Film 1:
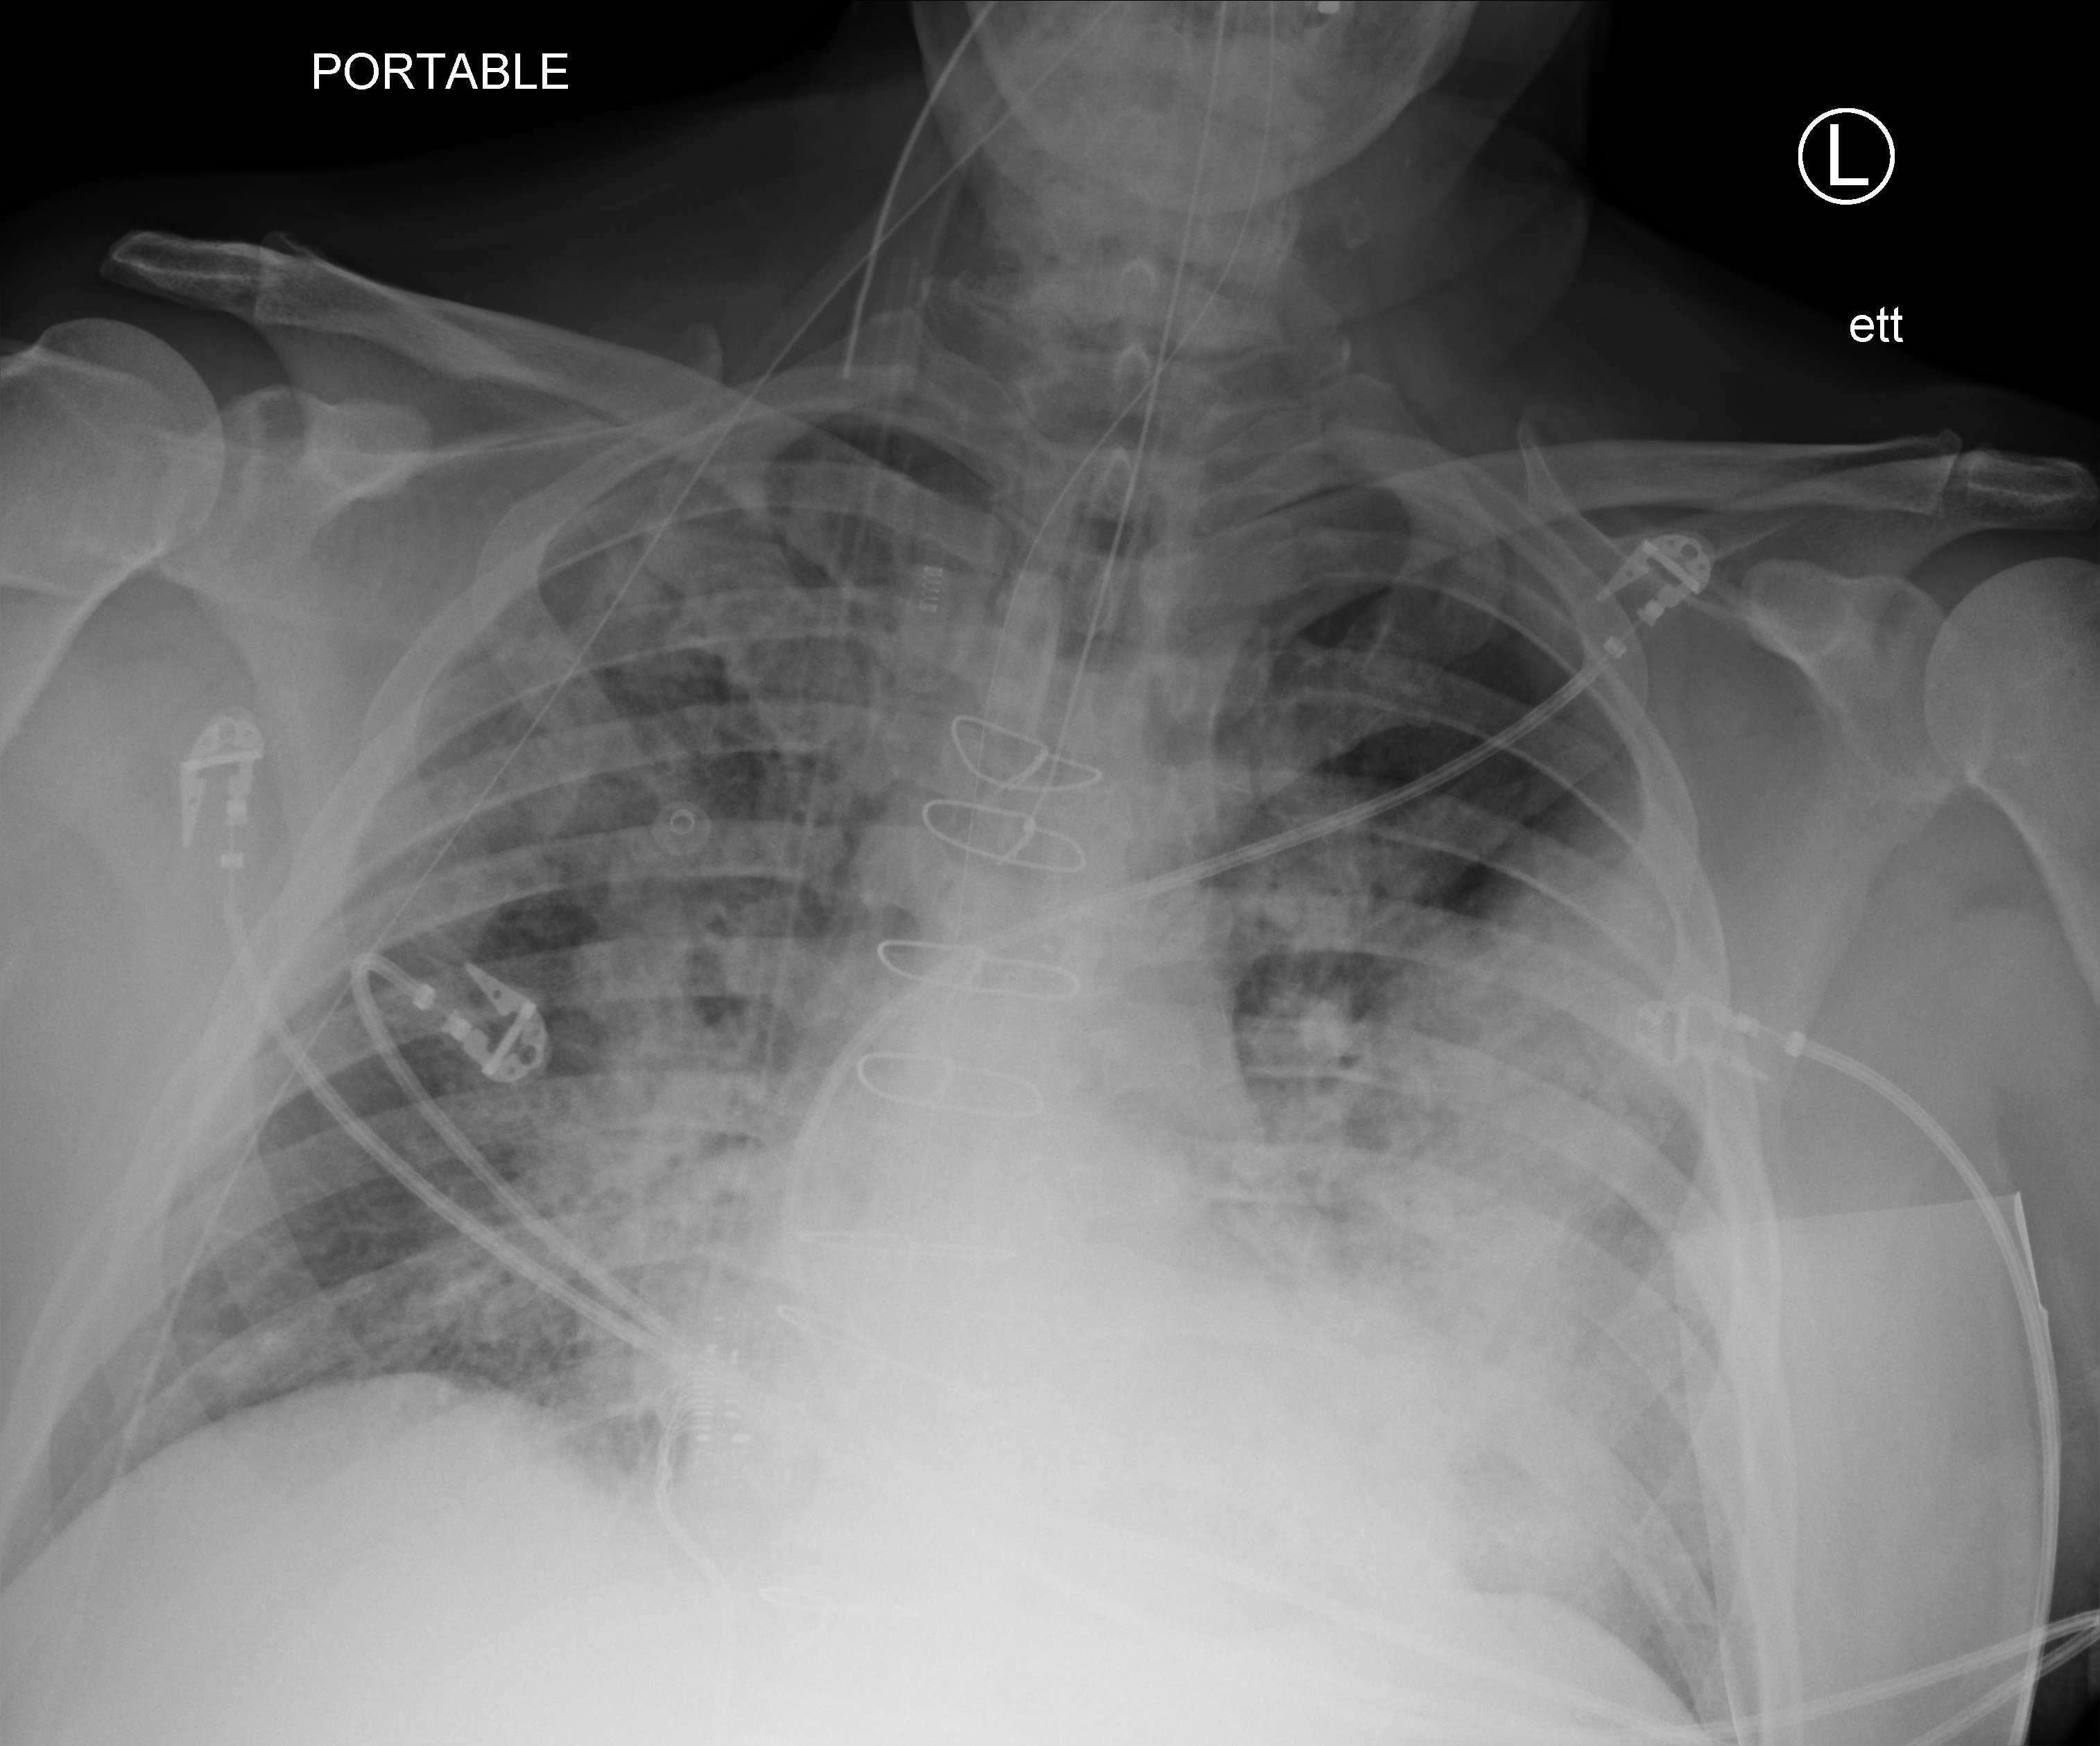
Frontal chest radiograph.
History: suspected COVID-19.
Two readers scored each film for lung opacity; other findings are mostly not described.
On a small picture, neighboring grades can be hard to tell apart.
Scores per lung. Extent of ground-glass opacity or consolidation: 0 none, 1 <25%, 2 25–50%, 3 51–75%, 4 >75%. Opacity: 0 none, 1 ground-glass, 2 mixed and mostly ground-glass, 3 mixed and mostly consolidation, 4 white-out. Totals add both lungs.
{"reads": [{"right_extent": 4, "right_opacity": 2, "left_extent": 4, "left_opacity": 3}, {"right_extent": 4, "right_opacity": 2, "left_extent": 3, "left_opacity": 3}]}
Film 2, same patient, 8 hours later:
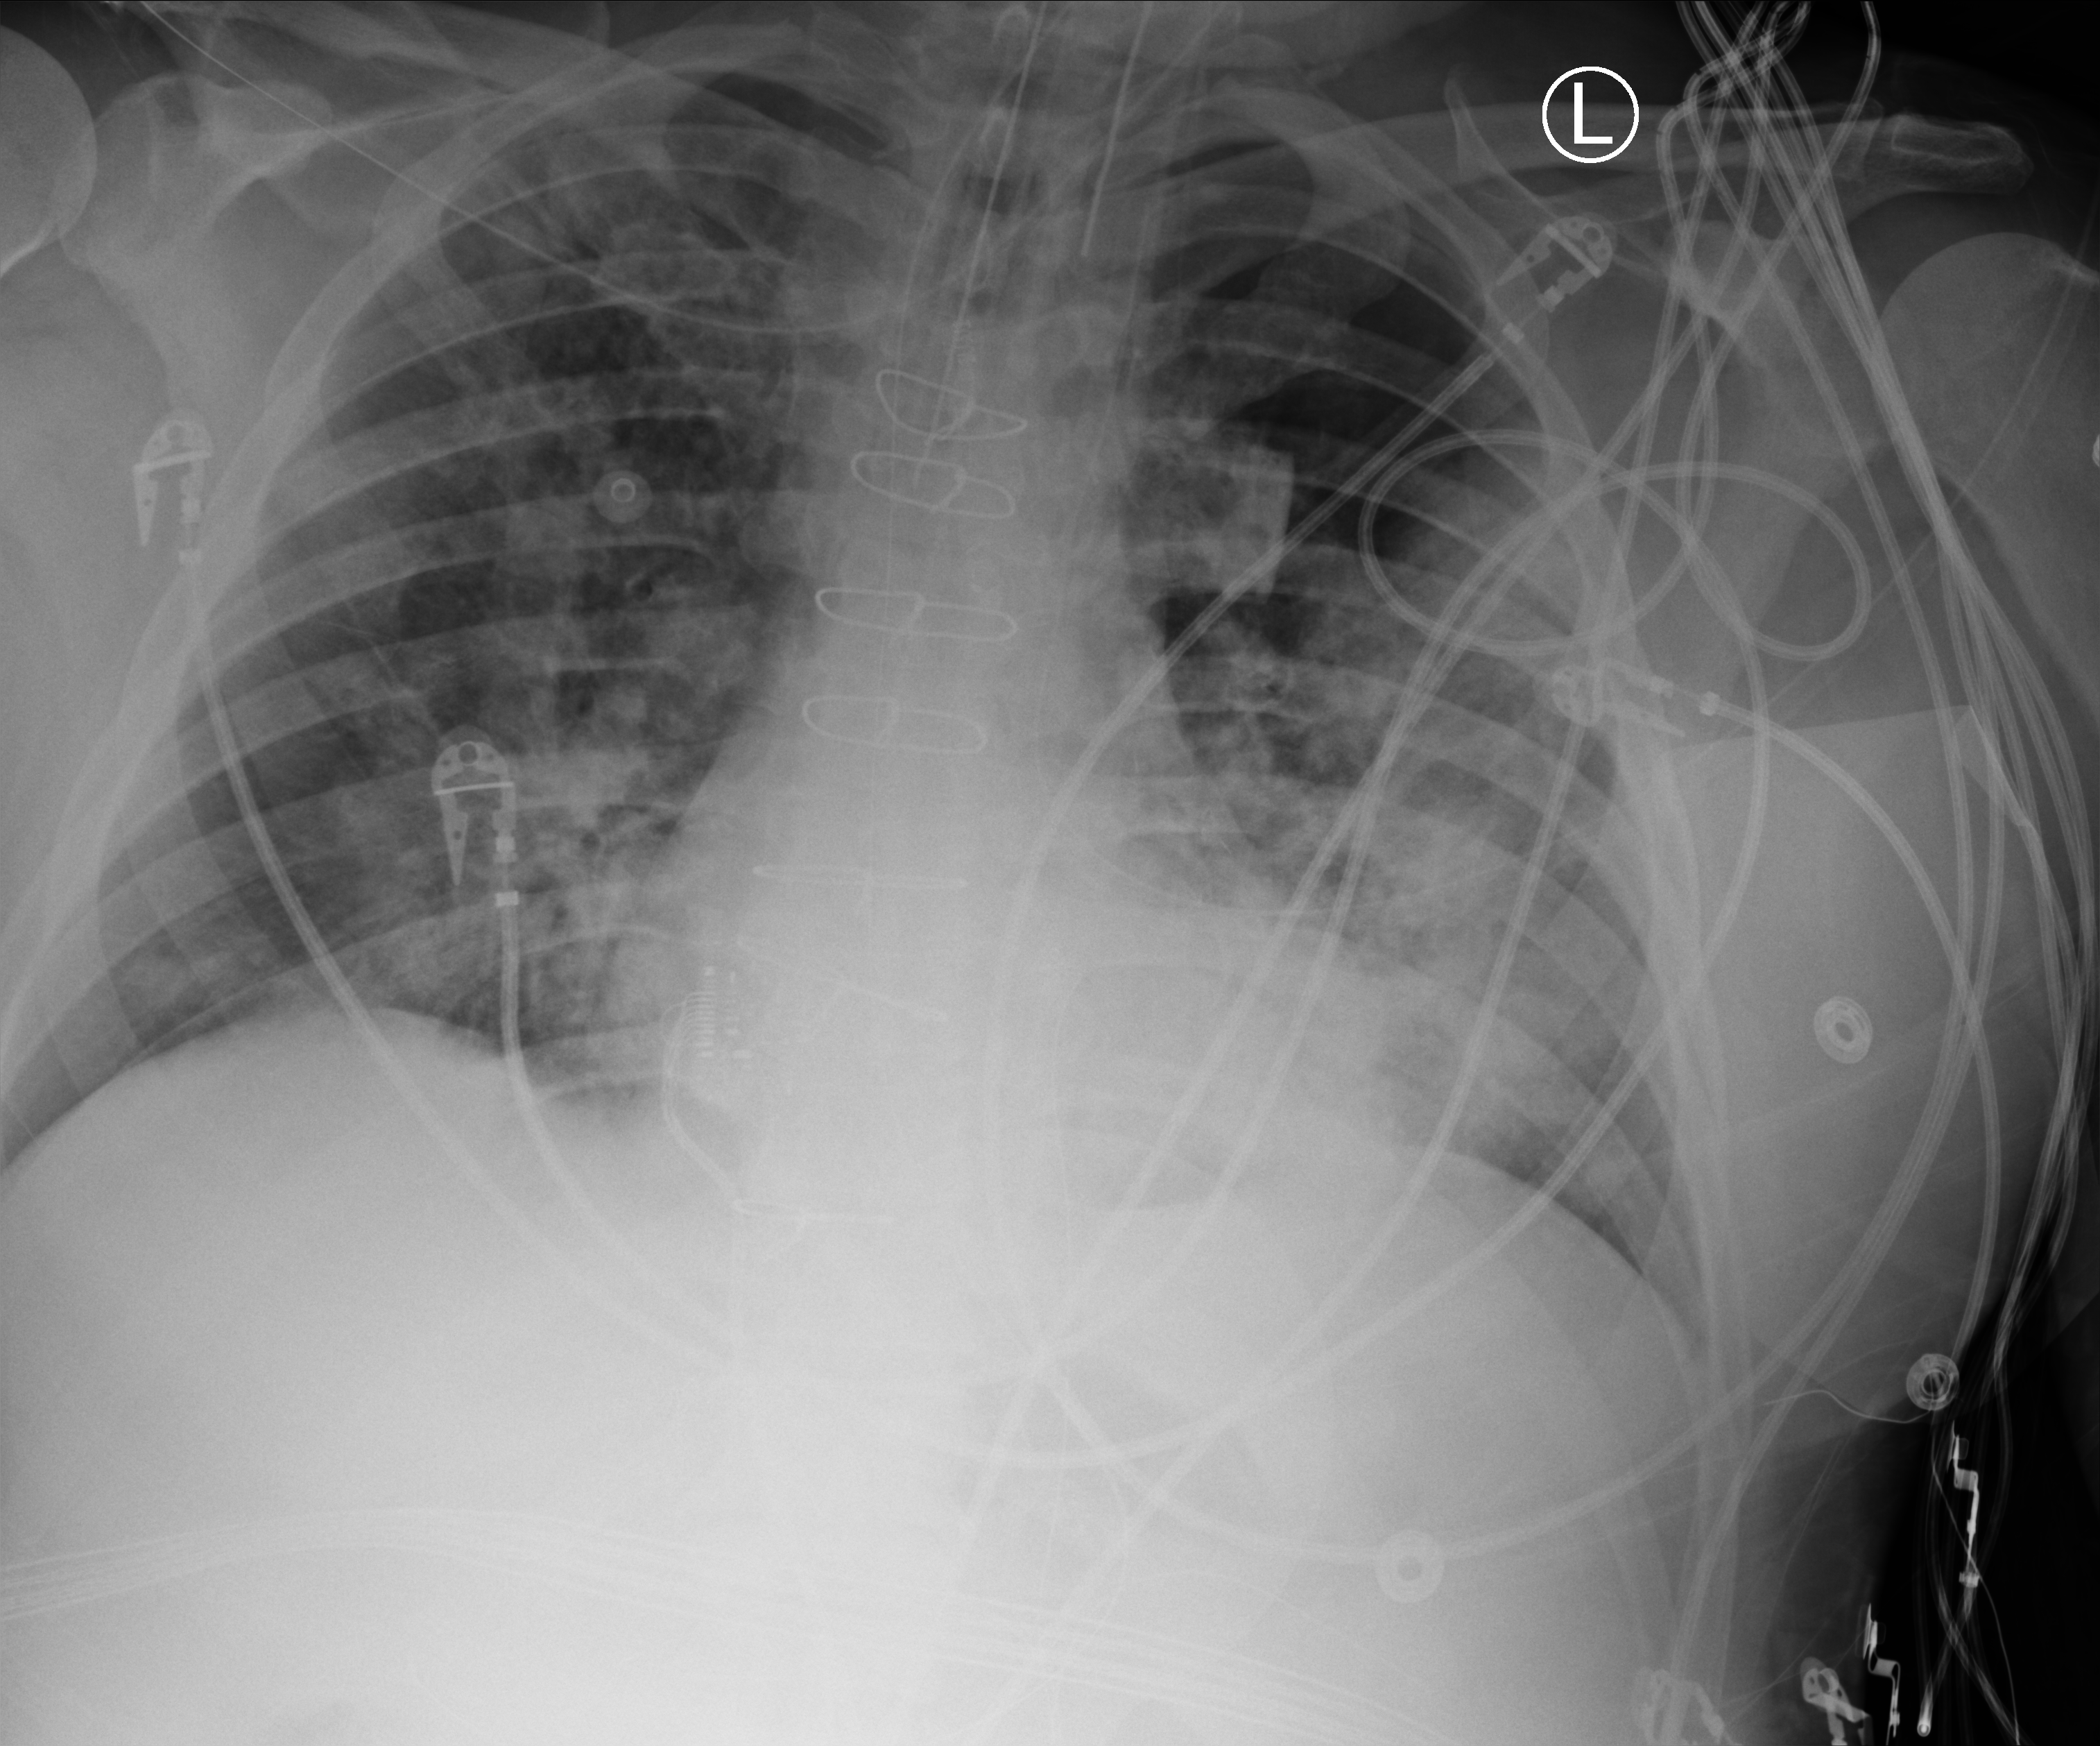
{"reads": [{"right_extent": 3, "right_opacity": 2, "left_extent": 3, "left_opacity": 3}, {"right_extent": 4, "right_opacity": 2, "left_extent": 3, "left_opacity": 3}]}
Note: left lung not entirely included.
Mean total extent fell from 7.5 of 8 on the first film to 6.5 on the last.